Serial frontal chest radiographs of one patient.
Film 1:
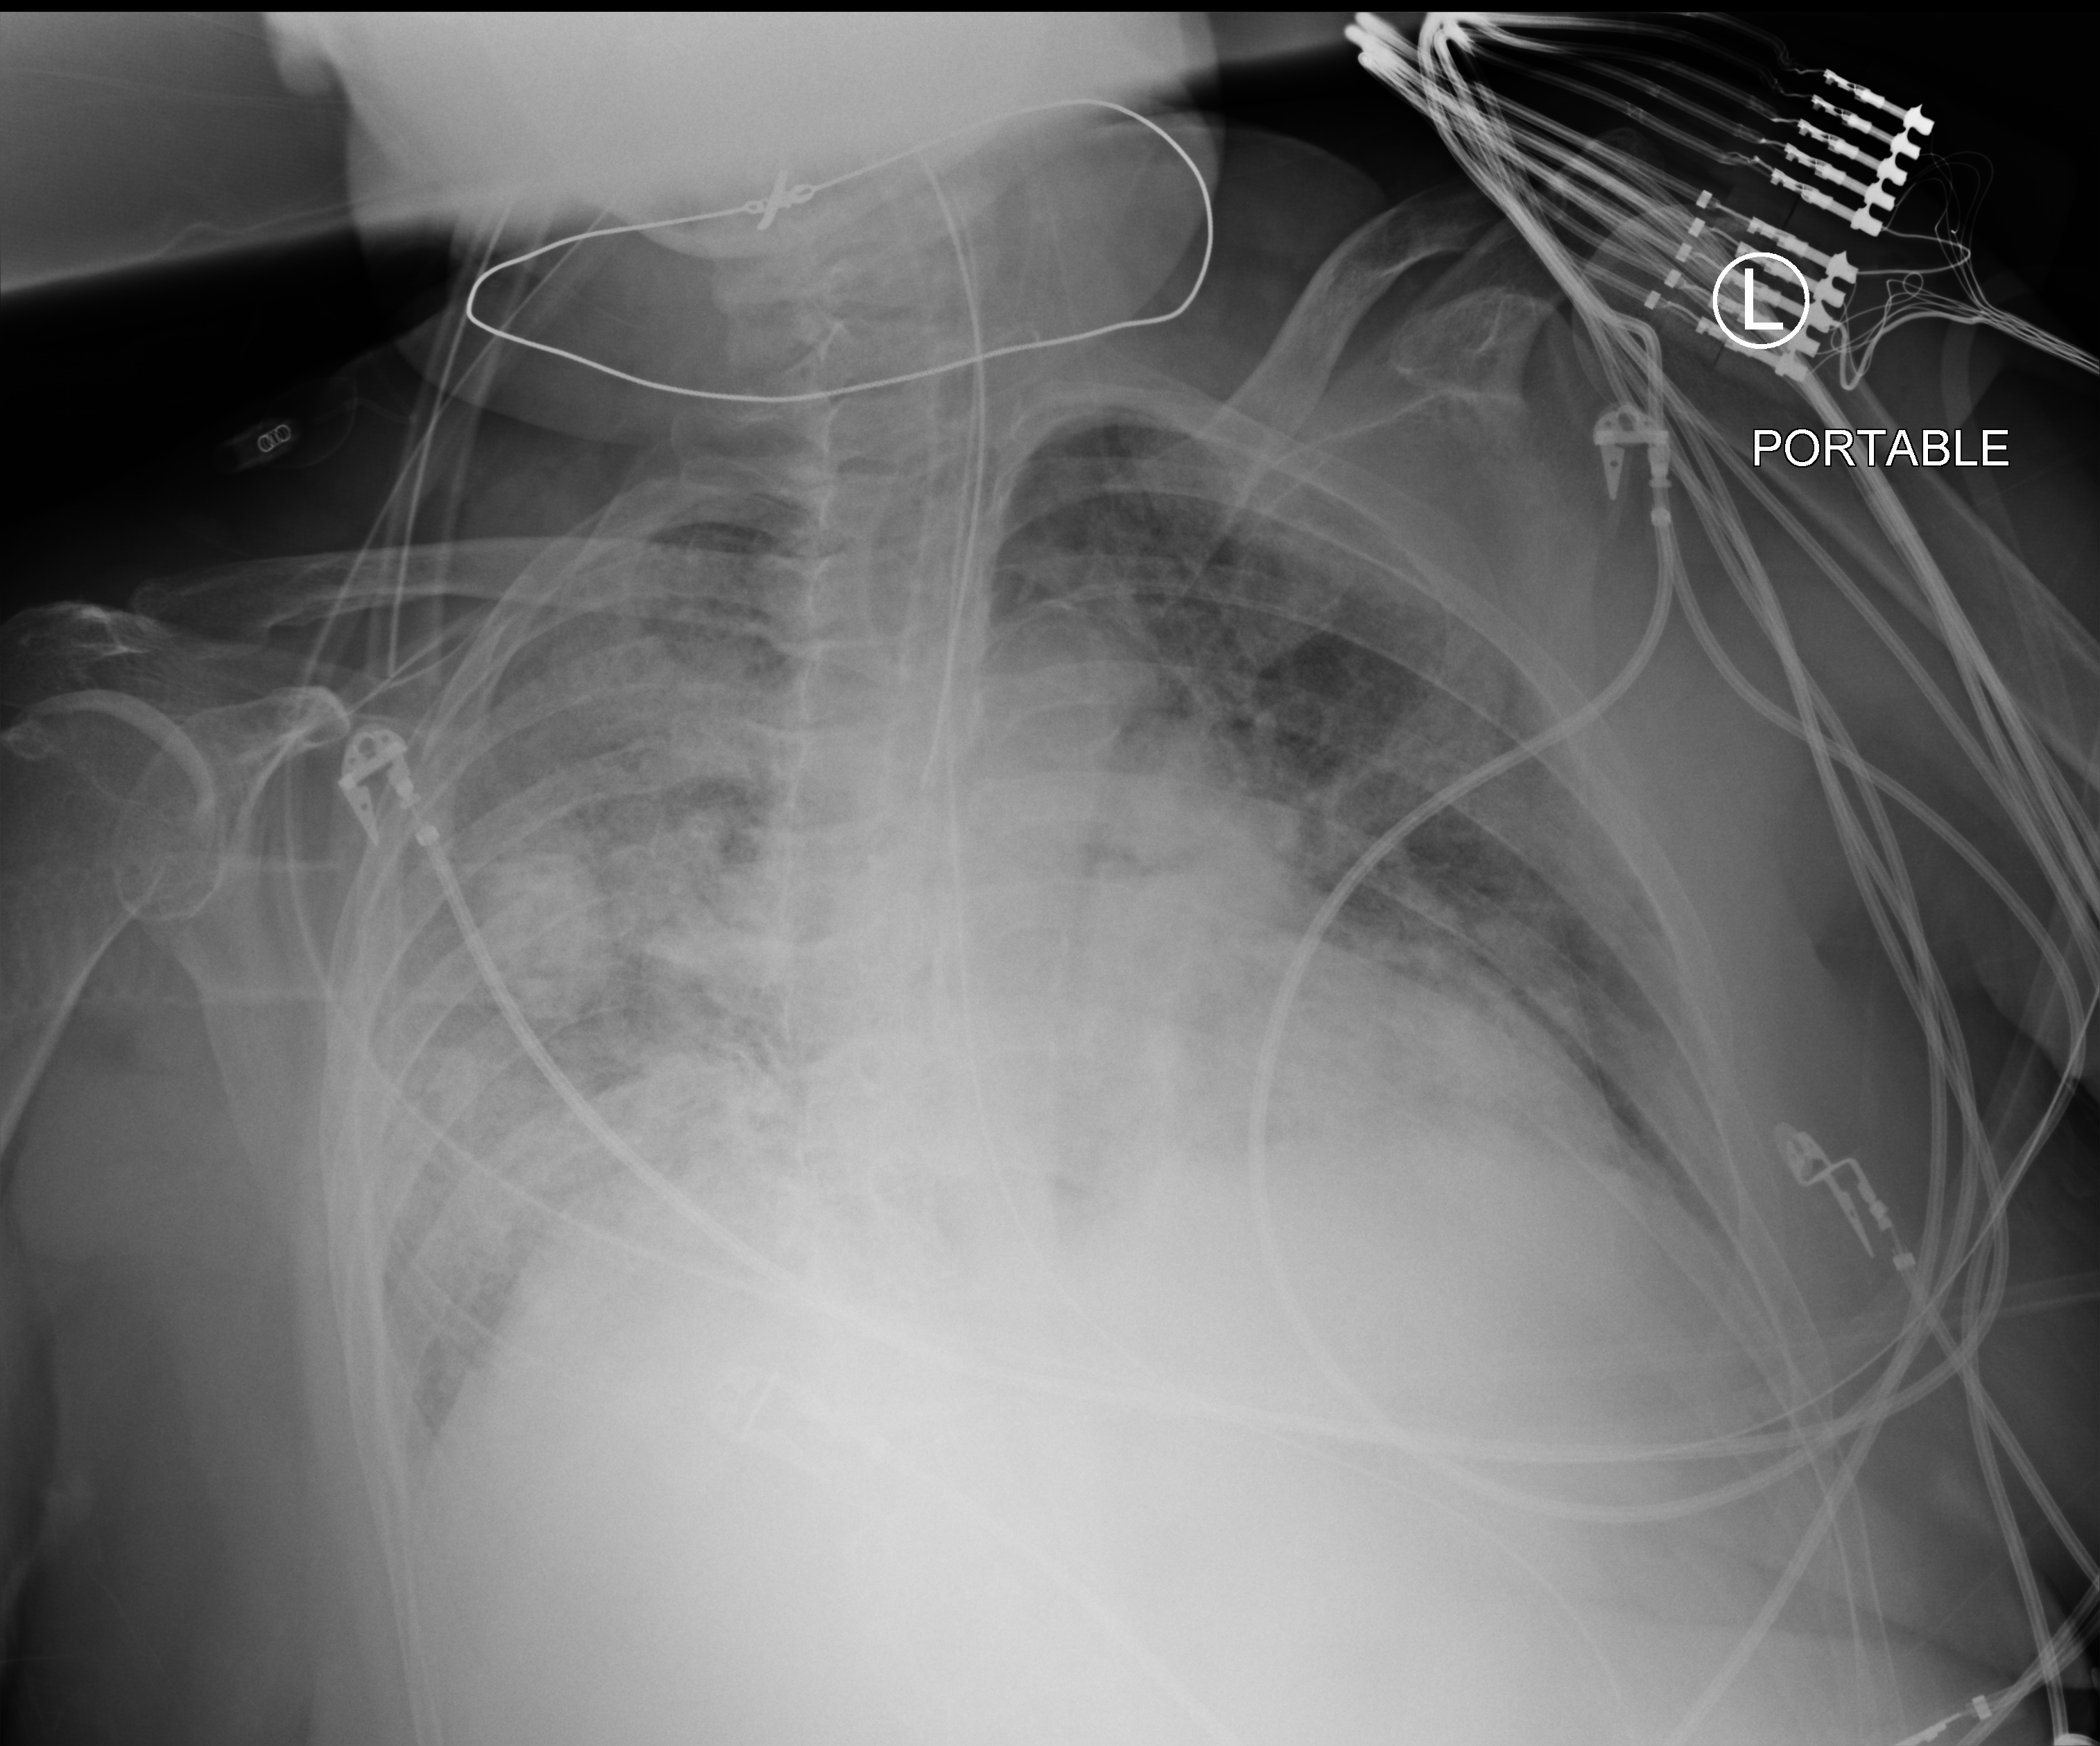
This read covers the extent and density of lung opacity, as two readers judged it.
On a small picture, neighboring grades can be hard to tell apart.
Right lung: the densest grade of opacity (grade 4, white-out), involving over 75%. Left lung: mixed opacity, mostly ground-glass, involving 51–100% (readers differ).
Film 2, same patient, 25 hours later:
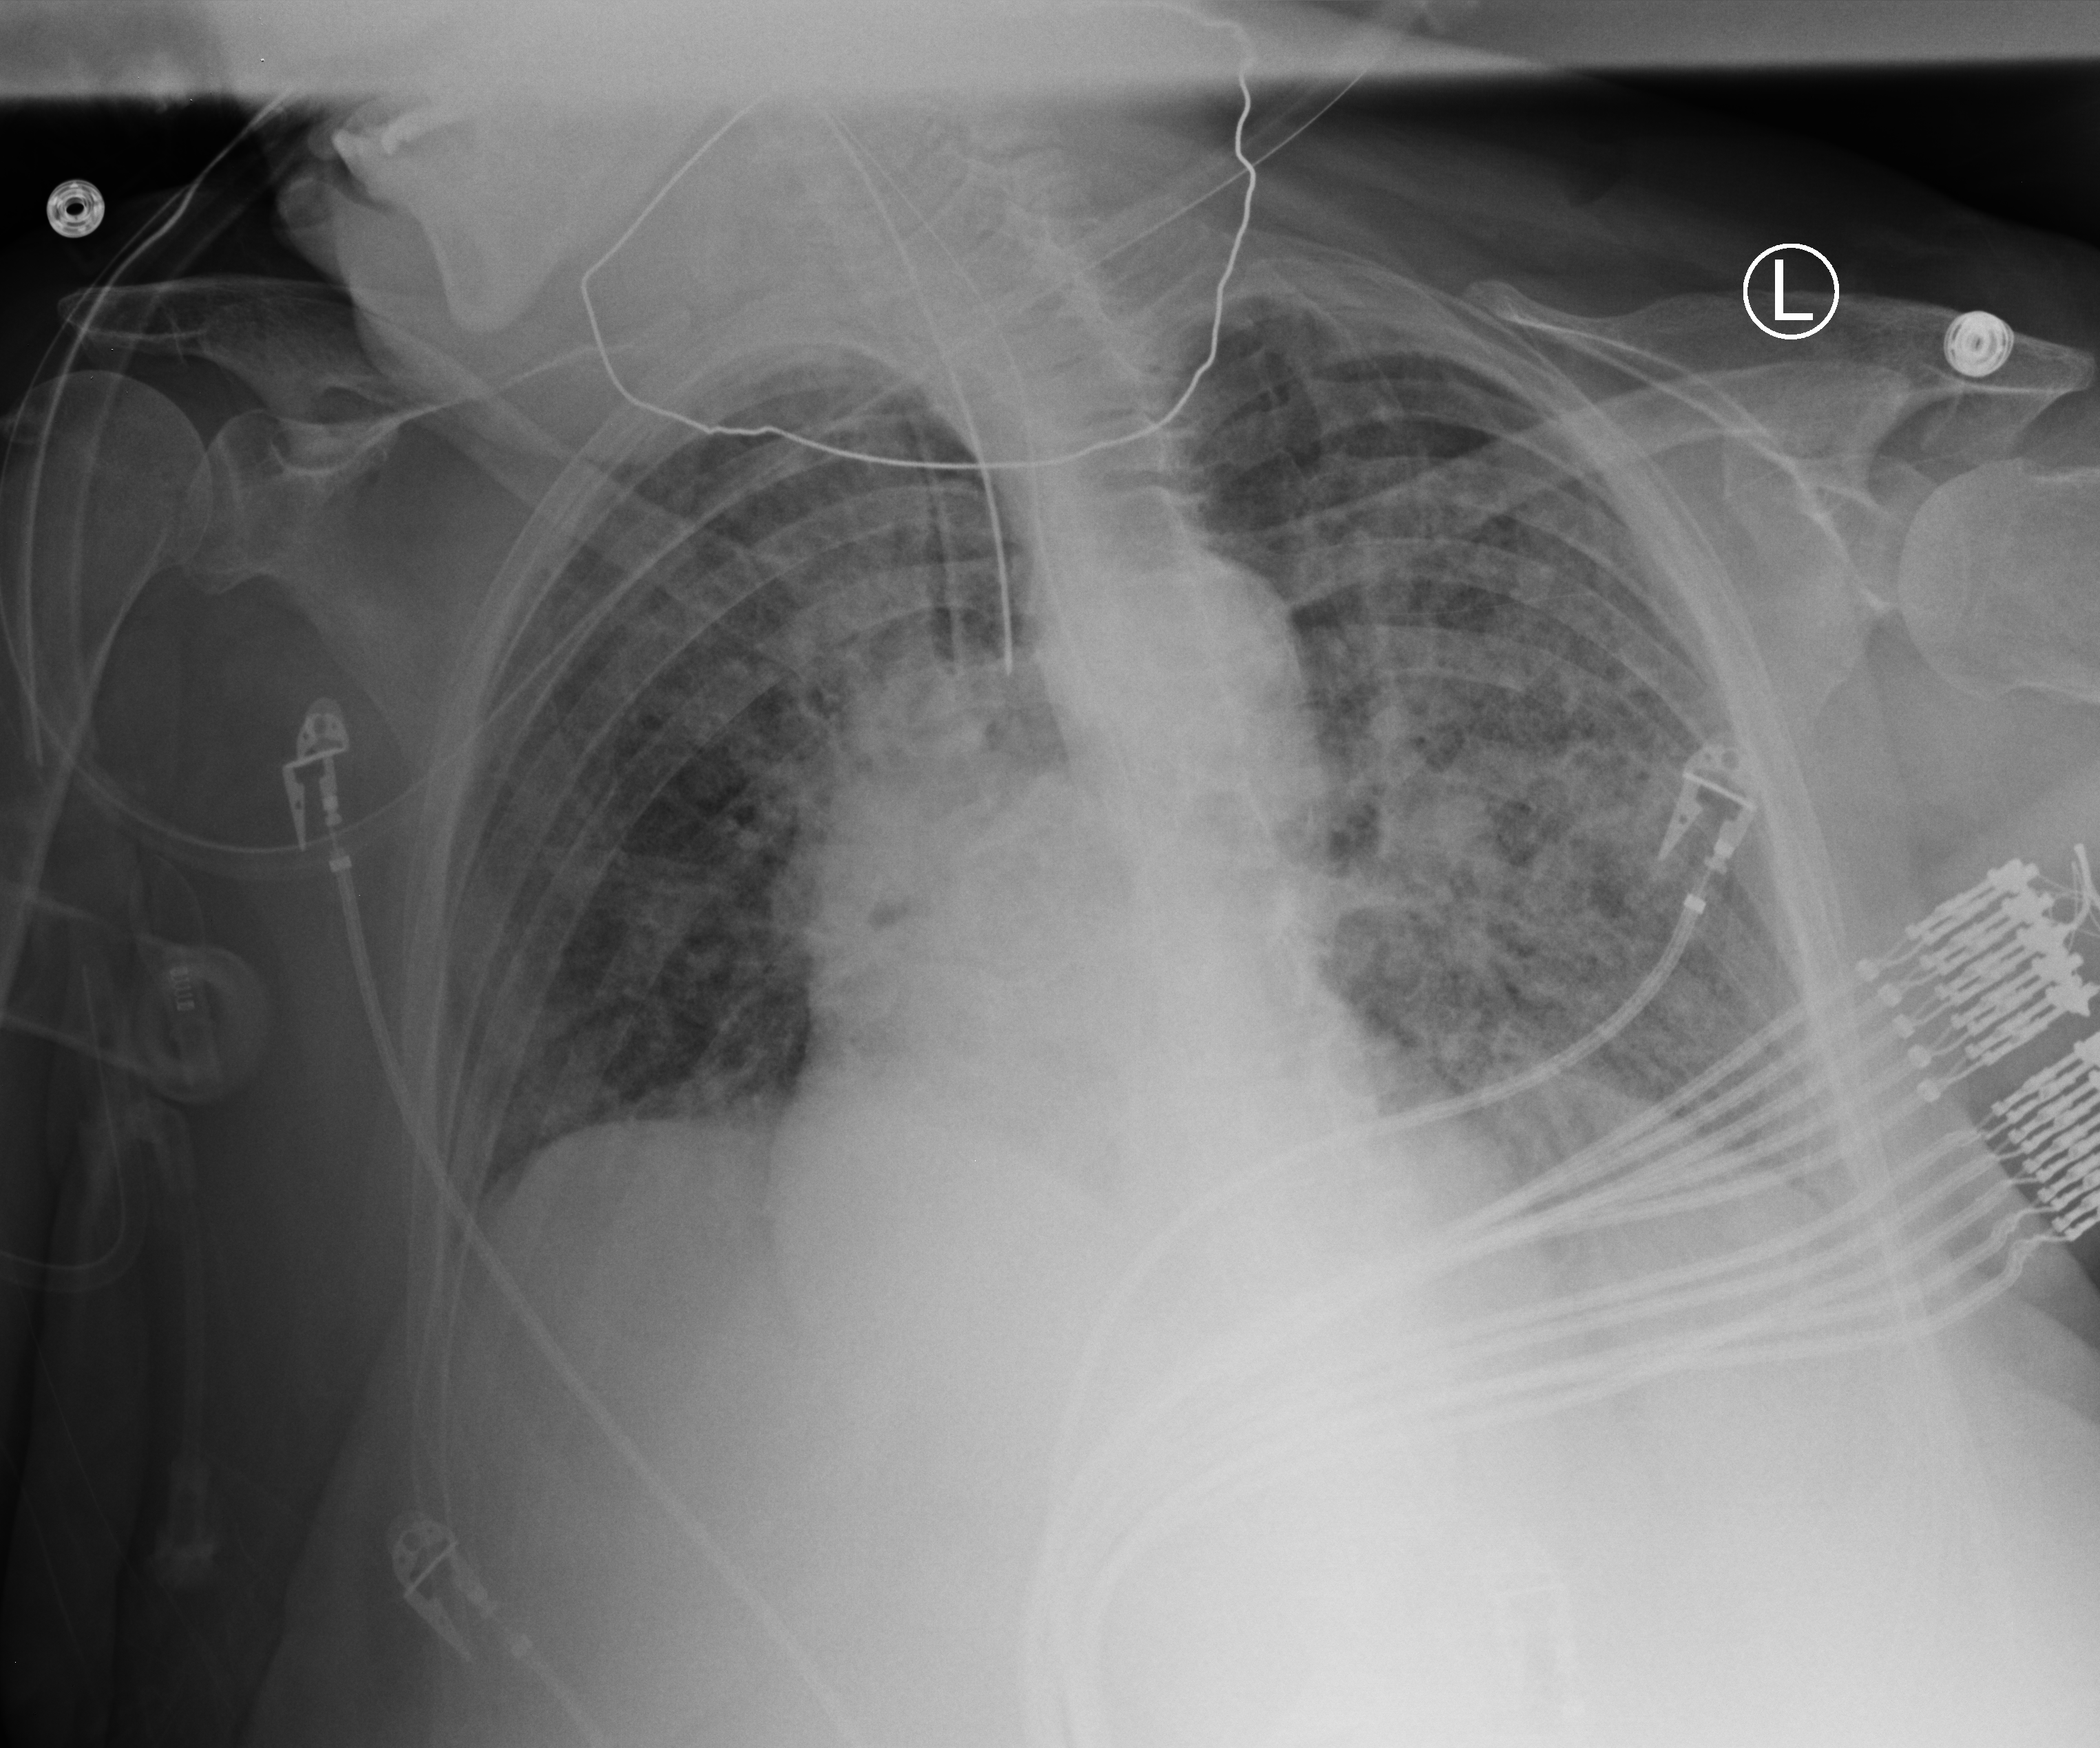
Right lung: one reader saw ground-glass opacity, involving 51–75%; the other saw mixed opacity, mostly ground-glass, involving over 75%. Left lung: one reader saw ground-glass opacity, involving over 75%; the other saw mixed opacity, mostly ground-glass, involving over 75%.
The first and last films have the same mean total extent, 7.5 of 8.